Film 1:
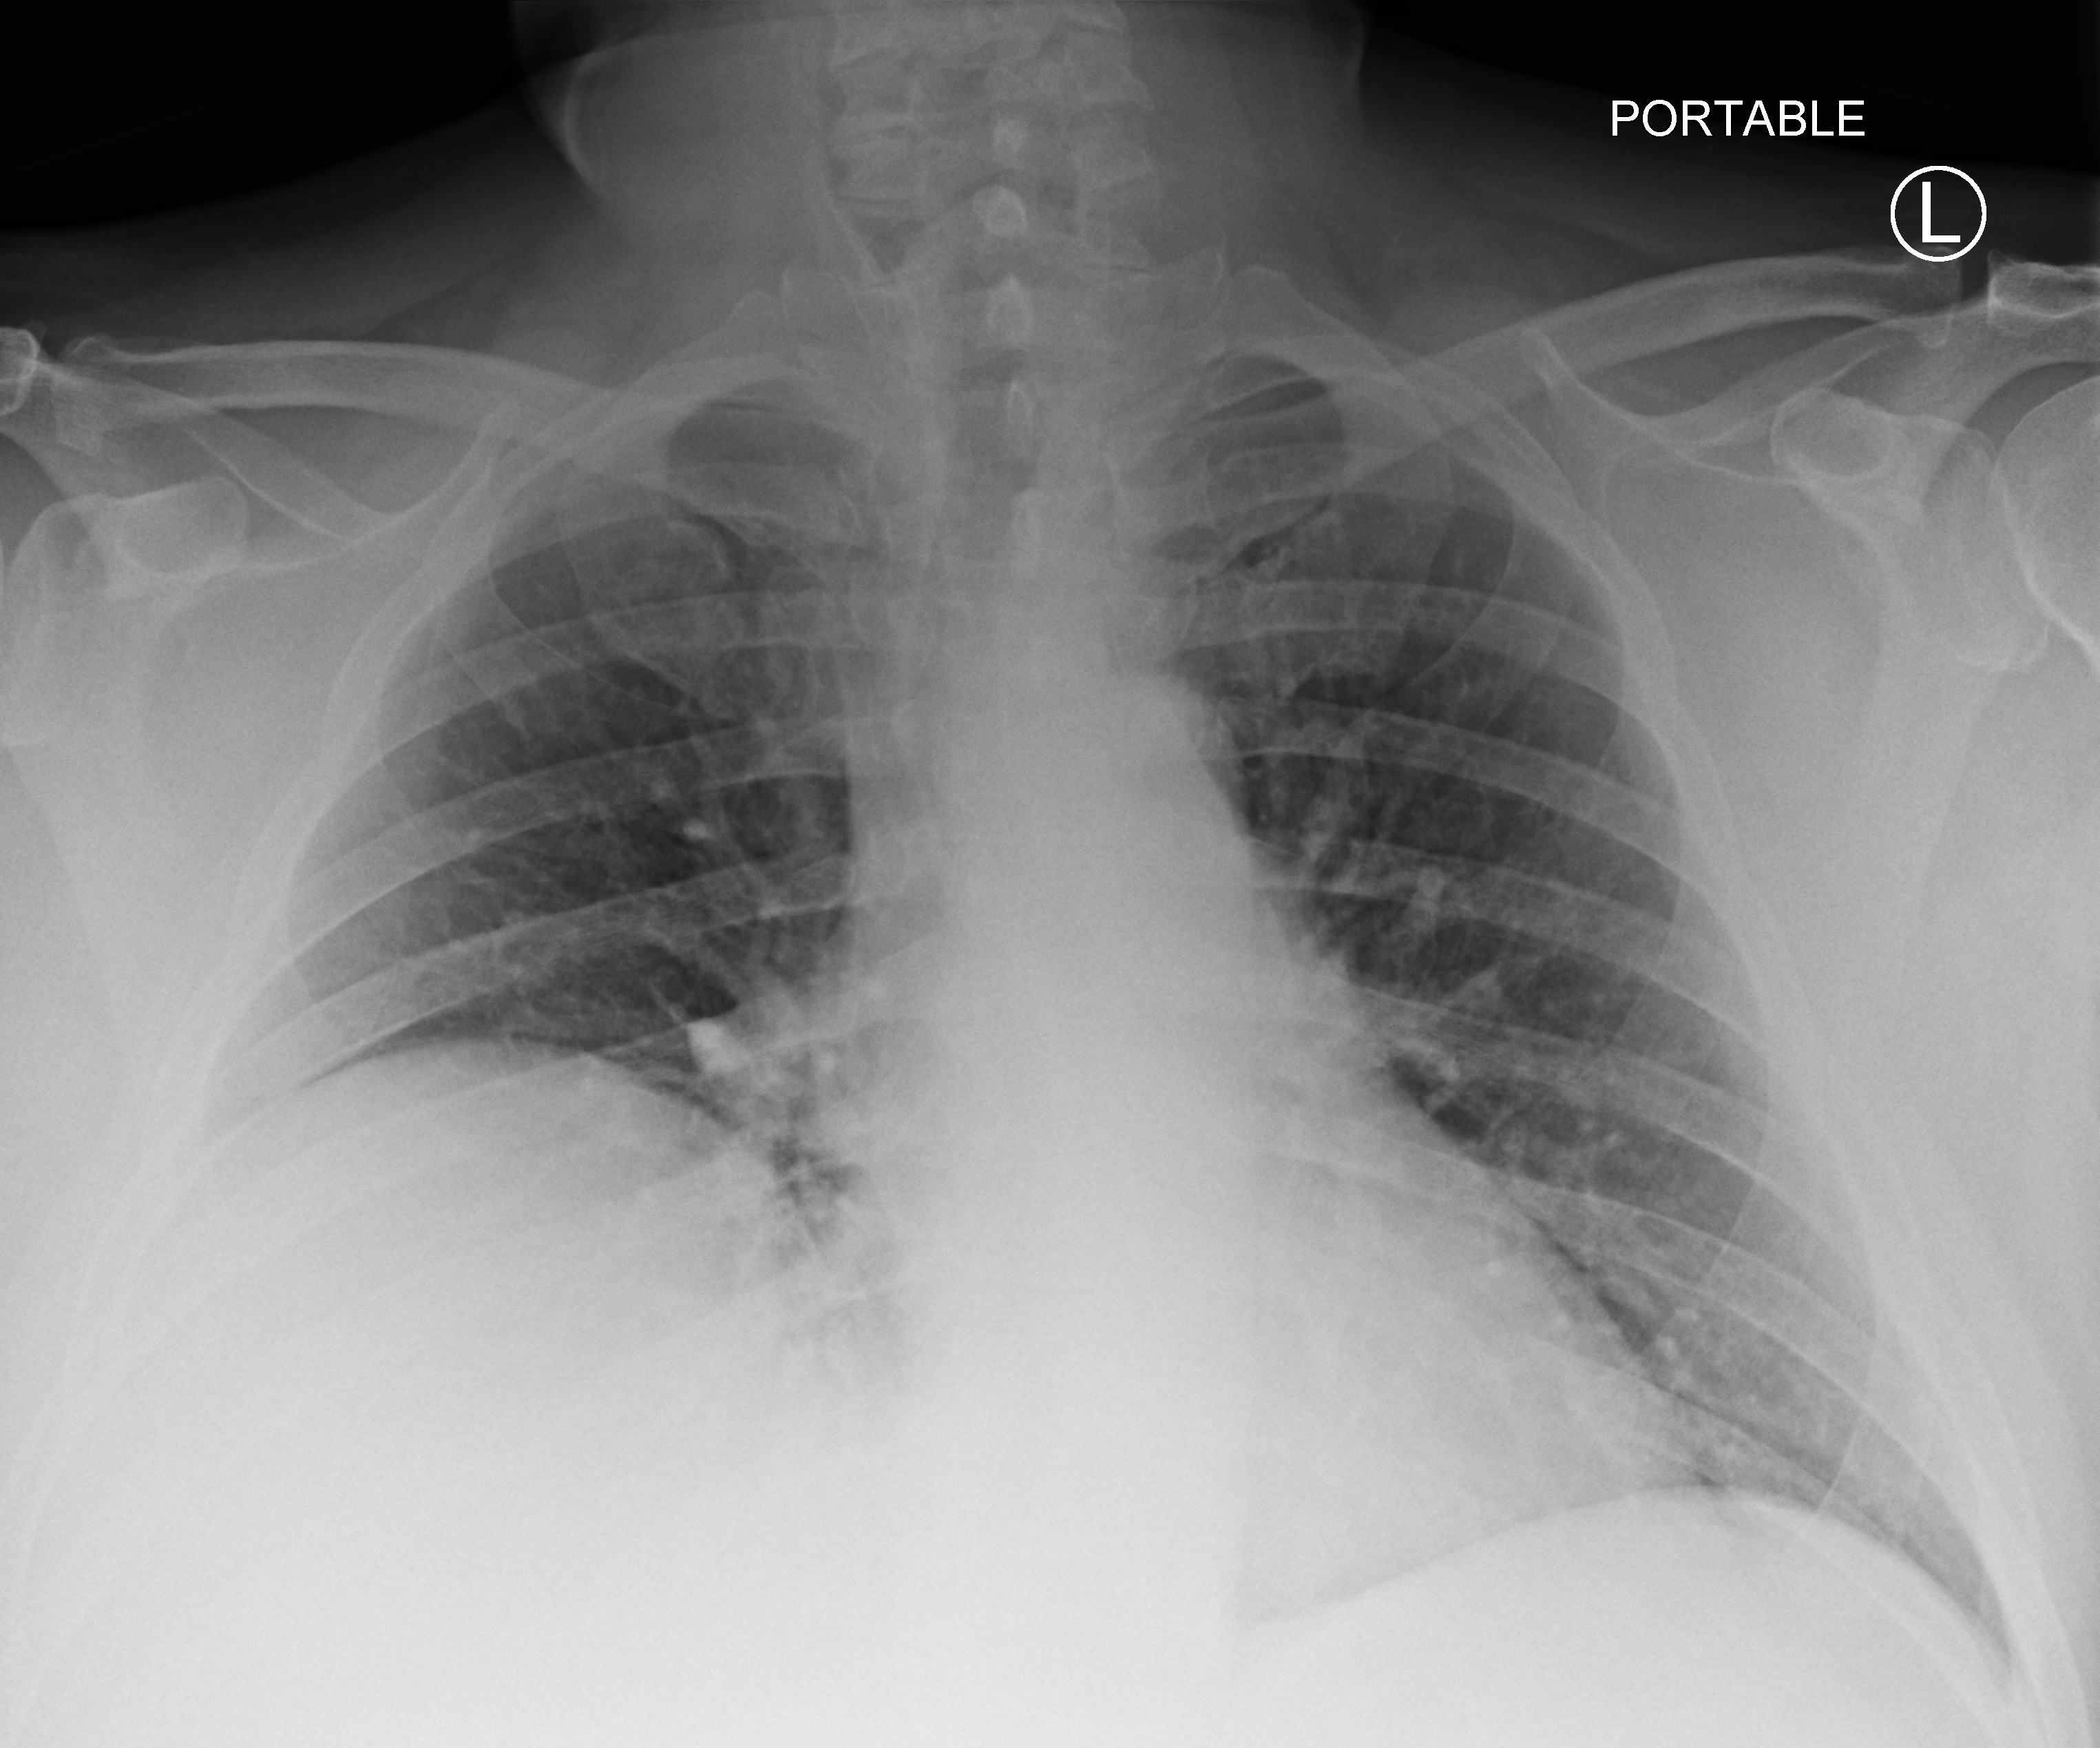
Frontal chest film.
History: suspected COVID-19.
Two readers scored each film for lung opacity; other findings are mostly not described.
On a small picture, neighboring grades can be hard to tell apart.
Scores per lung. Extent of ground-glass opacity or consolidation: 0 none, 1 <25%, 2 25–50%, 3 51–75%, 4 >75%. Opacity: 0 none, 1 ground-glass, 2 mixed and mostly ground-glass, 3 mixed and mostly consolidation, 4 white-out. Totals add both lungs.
{"reads": [{"right_extent": 0, "right_opacity": 0, "left_extent": 0, "left_opacity": 0}, {"right_extent": 0, "right_opacity": 0, "left_extent": 0, "left_opacity": 0}]}
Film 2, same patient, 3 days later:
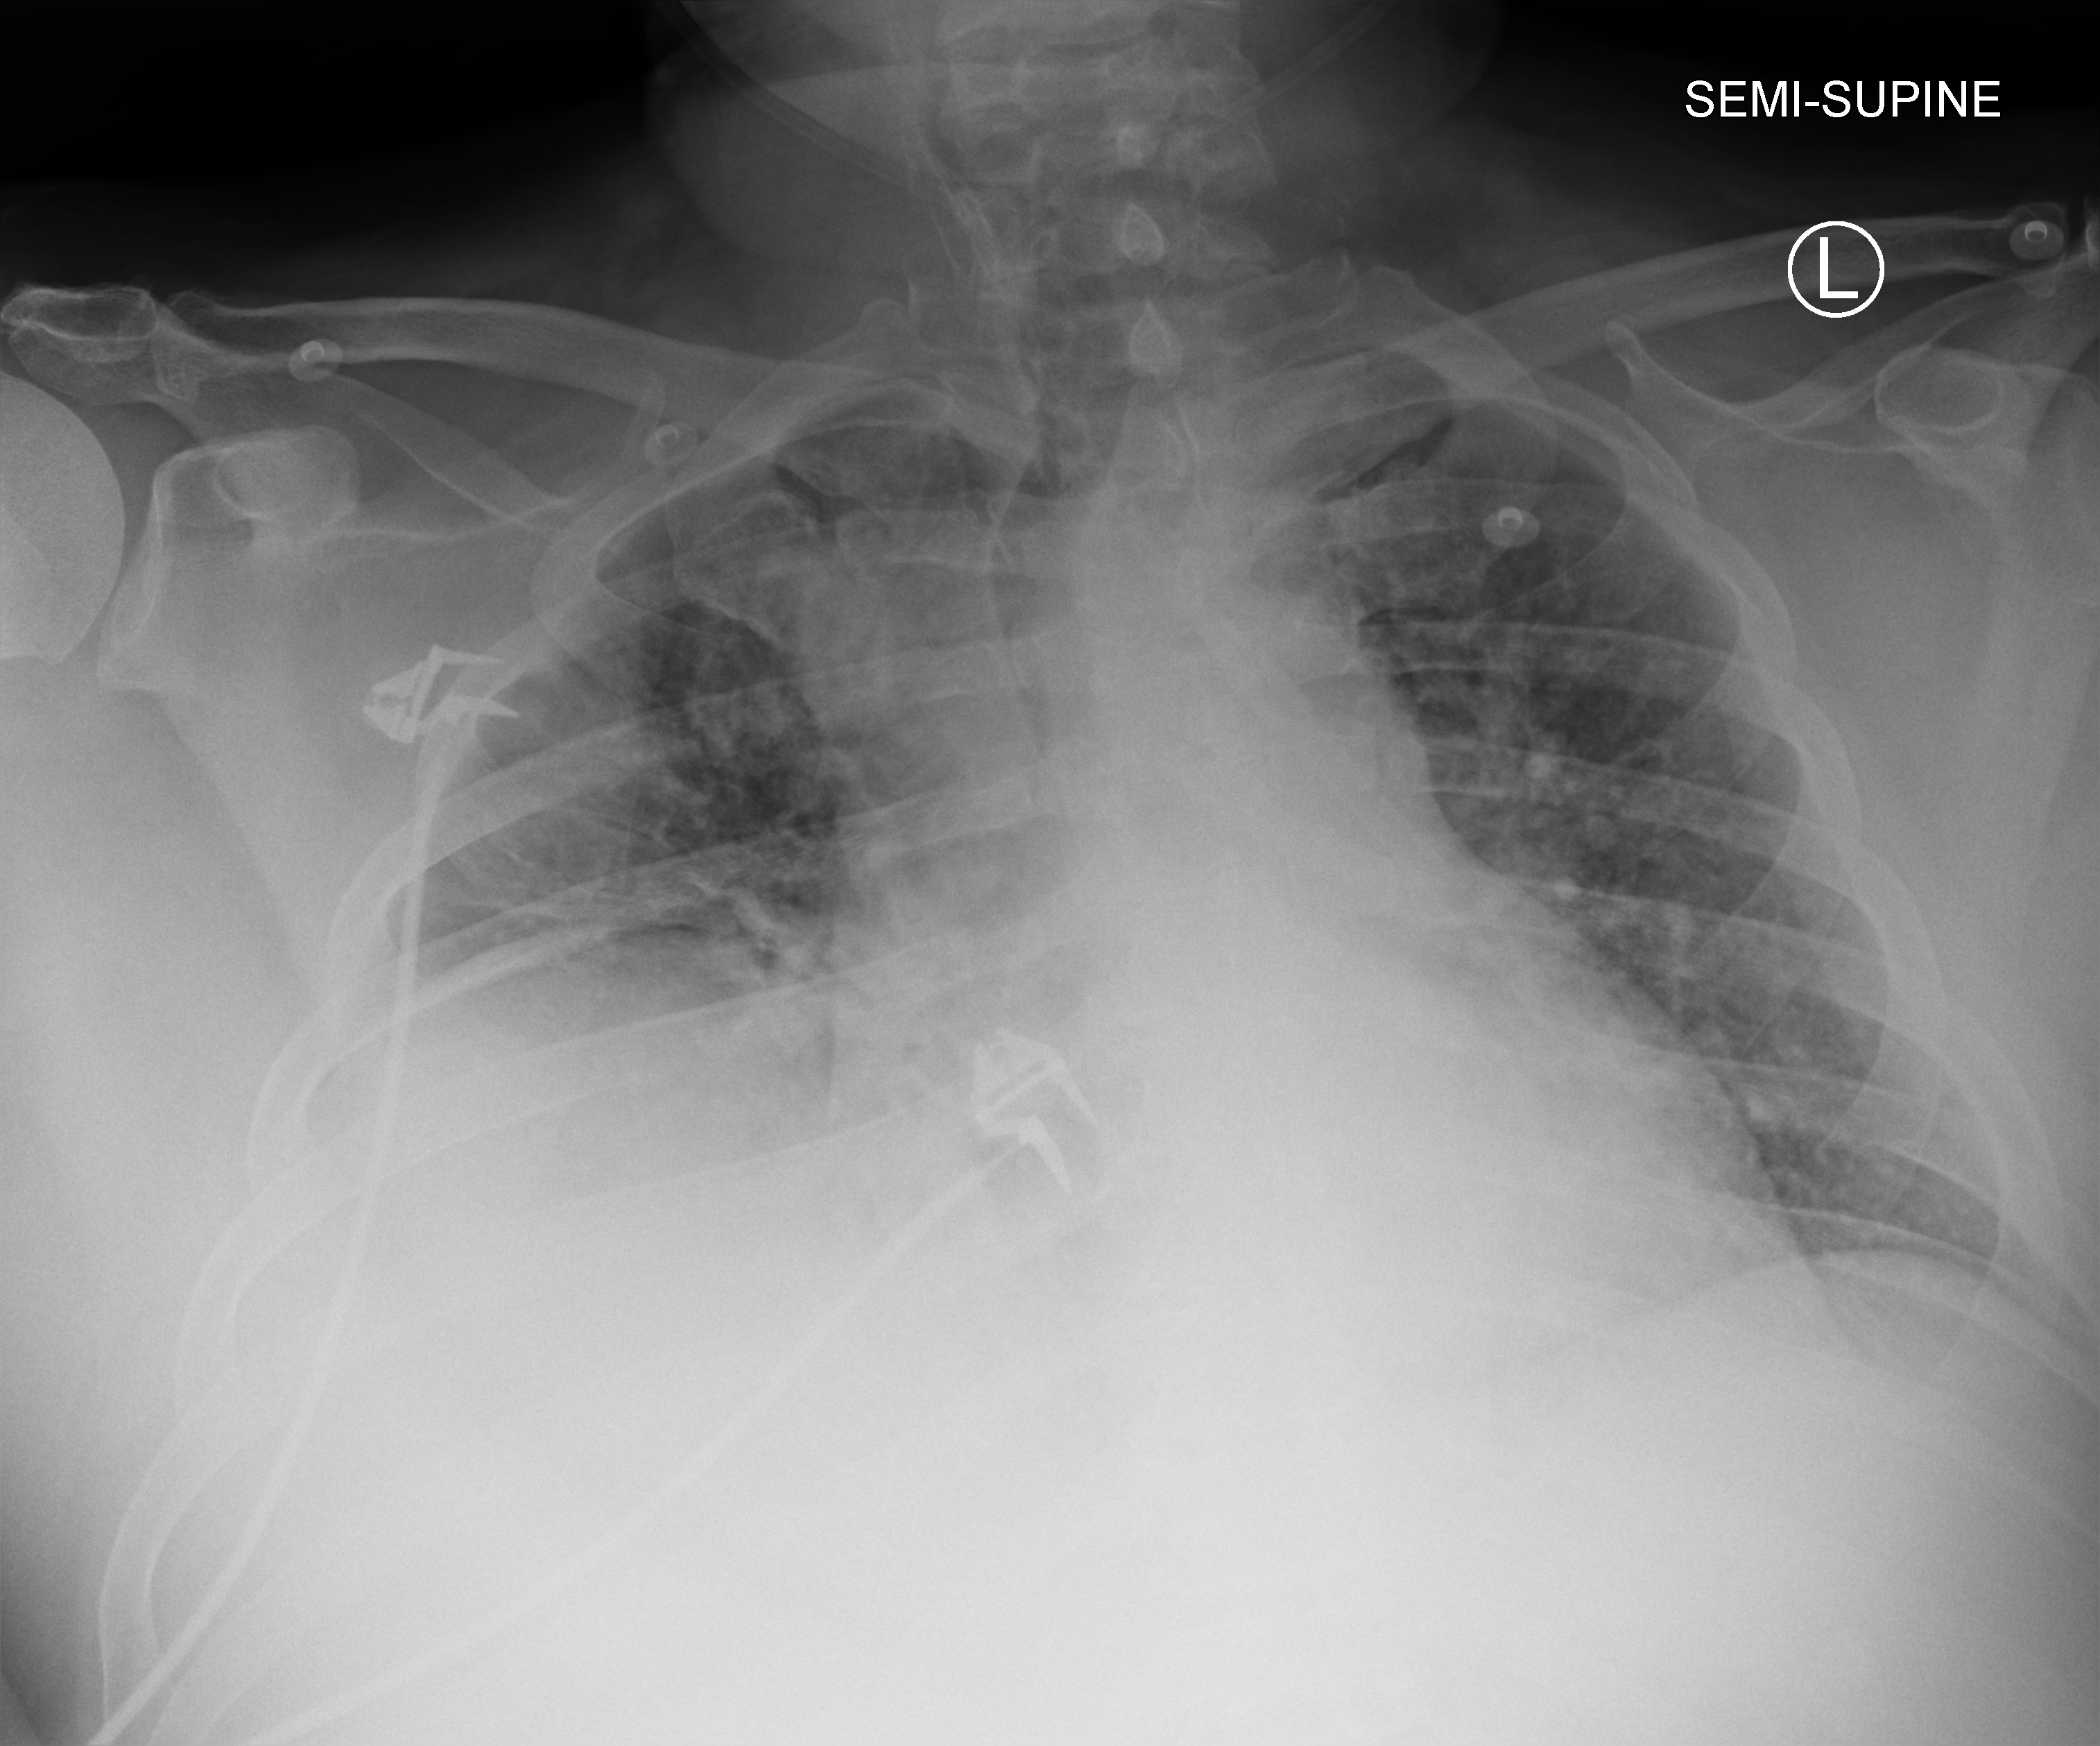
{"reads": [{"right_extent": 1, "right_opacity": 1, "left_extent": 0, "left_opacity": 0}, {"right_extent": 1, "right_opacity": 1, "left_extent": 0, "left_opacity": 0}]}
Note: minimal bibasilar airspace disease.
From the first film to the last, mean total extent rose from 0 to 1 of 8.